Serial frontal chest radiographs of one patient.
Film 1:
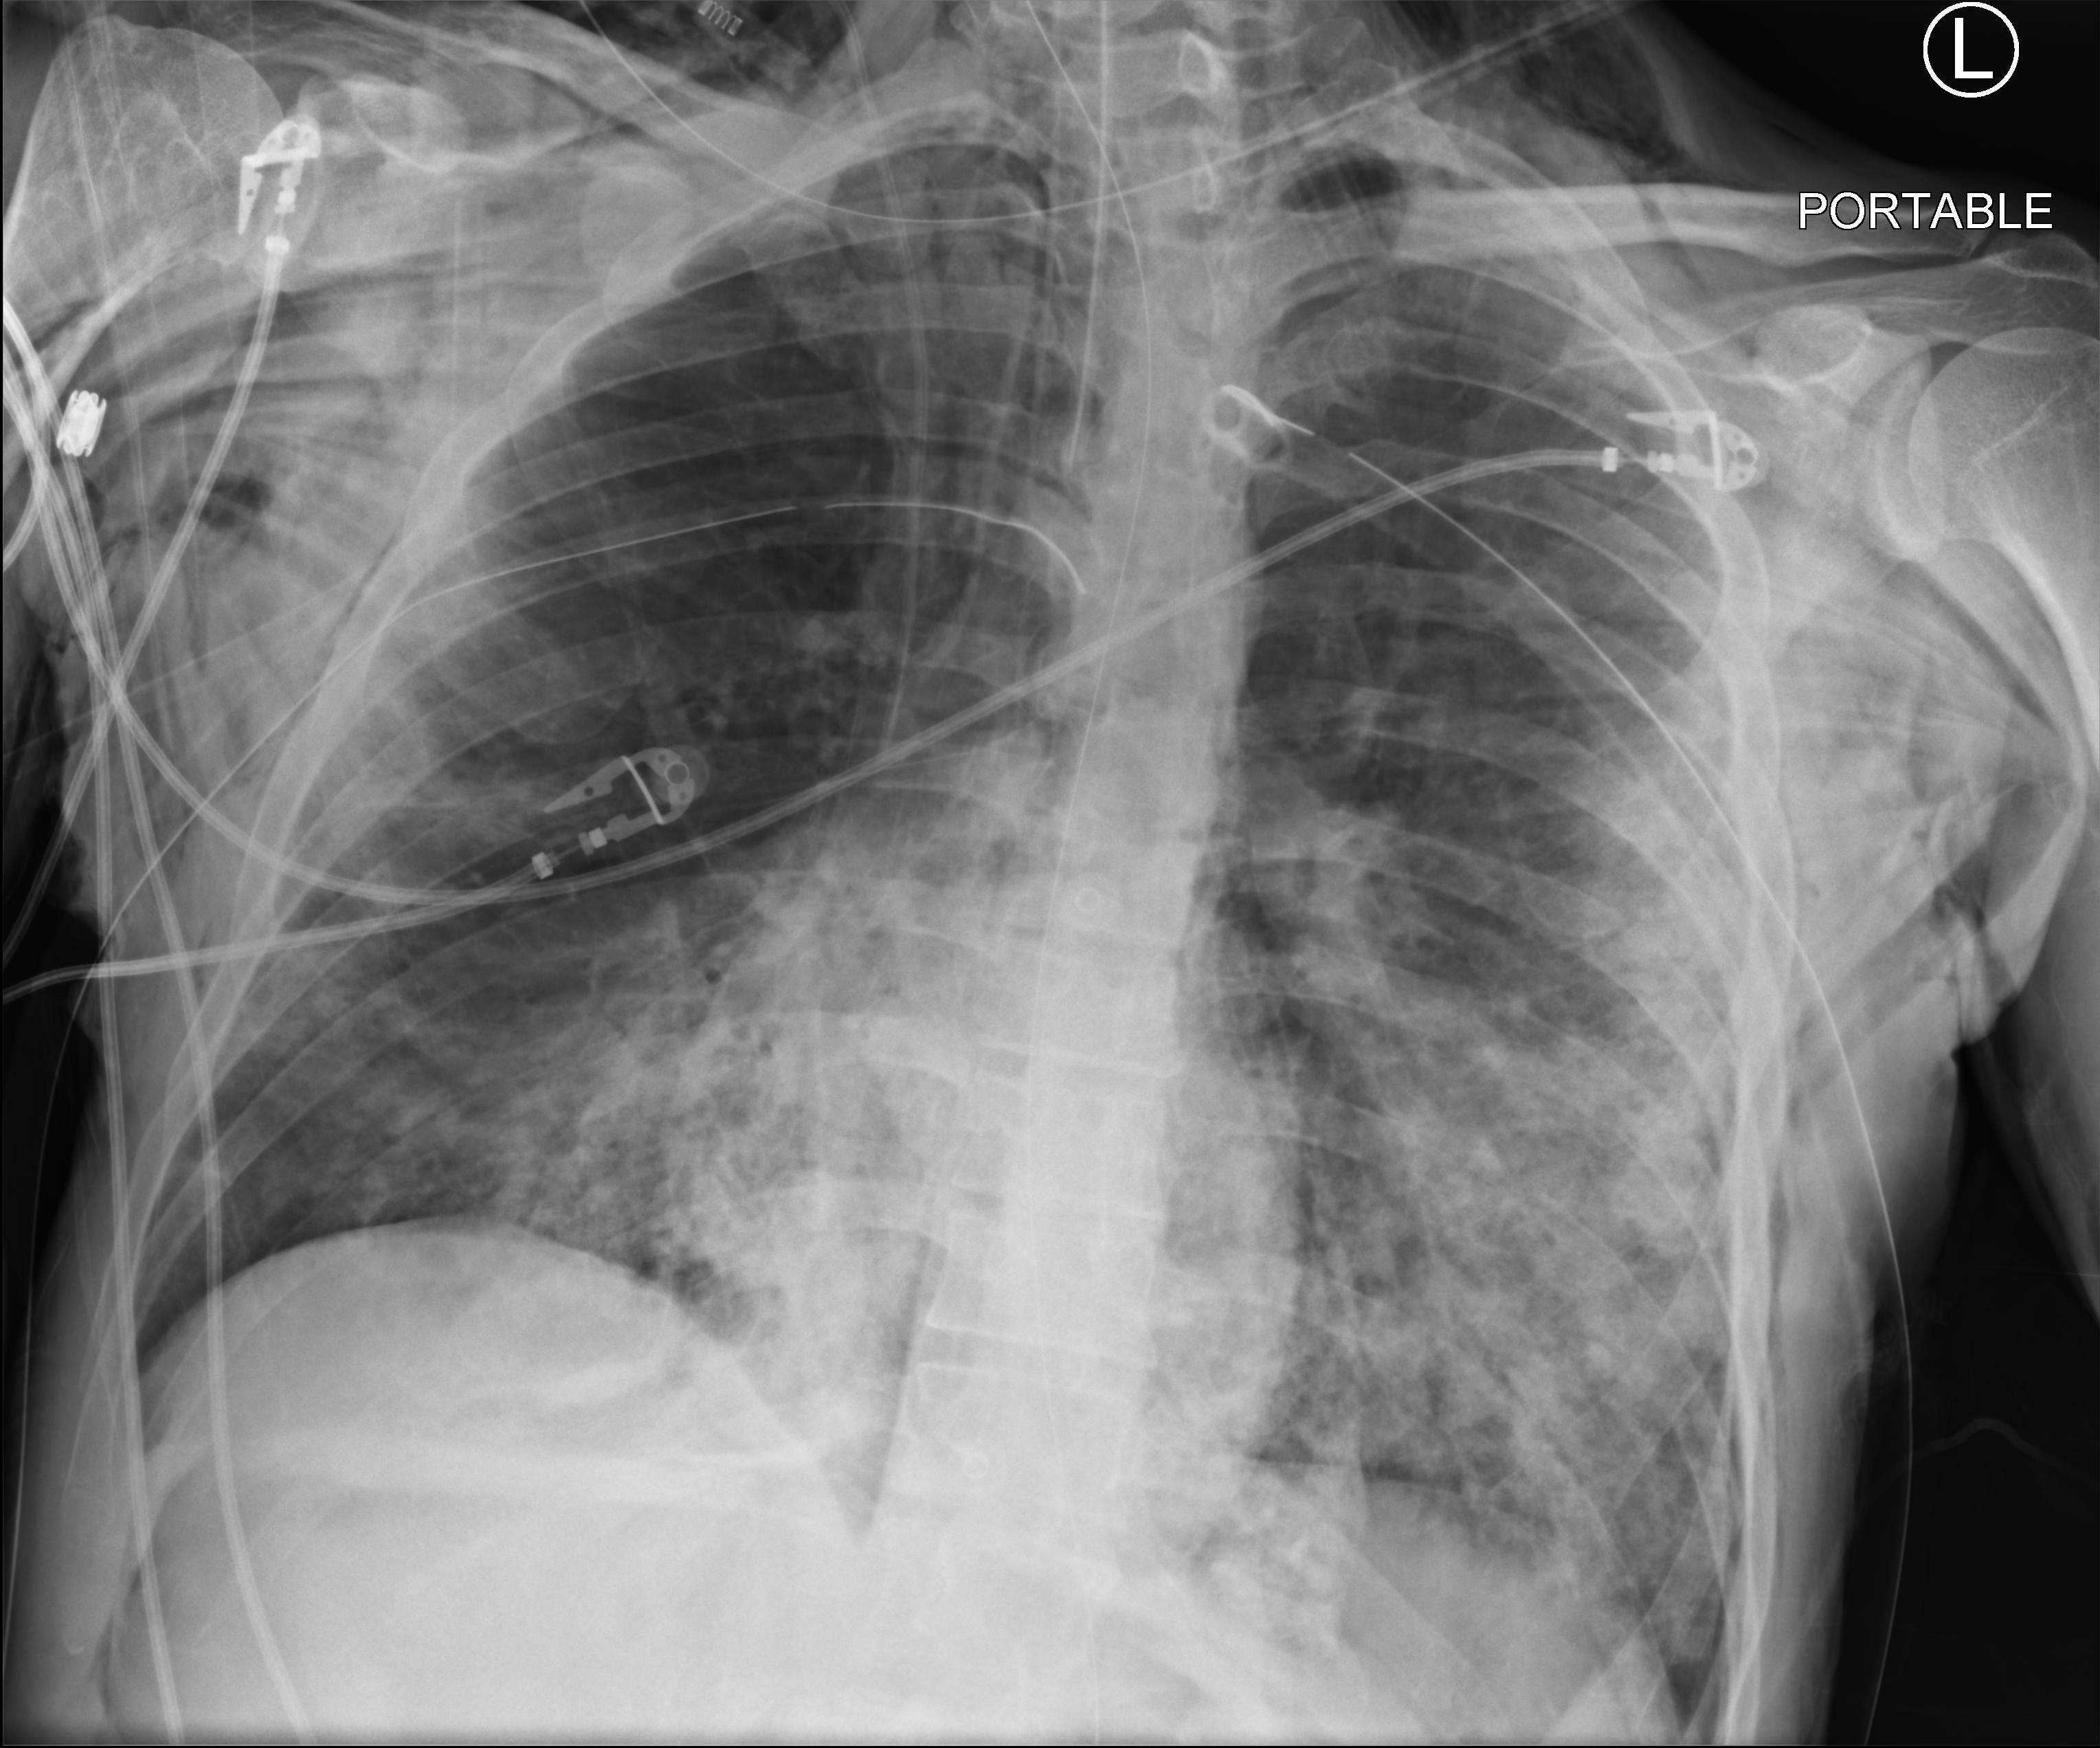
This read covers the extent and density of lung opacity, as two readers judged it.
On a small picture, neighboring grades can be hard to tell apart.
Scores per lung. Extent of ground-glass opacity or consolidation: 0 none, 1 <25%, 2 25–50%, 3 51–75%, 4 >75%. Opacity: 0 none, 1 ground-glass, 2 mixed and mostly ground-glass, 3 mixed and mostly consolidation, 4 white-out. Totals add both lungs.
{"reads": [{"right_extent": 2, "right_opacity": 1, "left_extent": 3, "left_opacity": 2}, {"right_extent": 1, "right_opacity": 2, "left_extent": 2, "left_opacity": 2}]}
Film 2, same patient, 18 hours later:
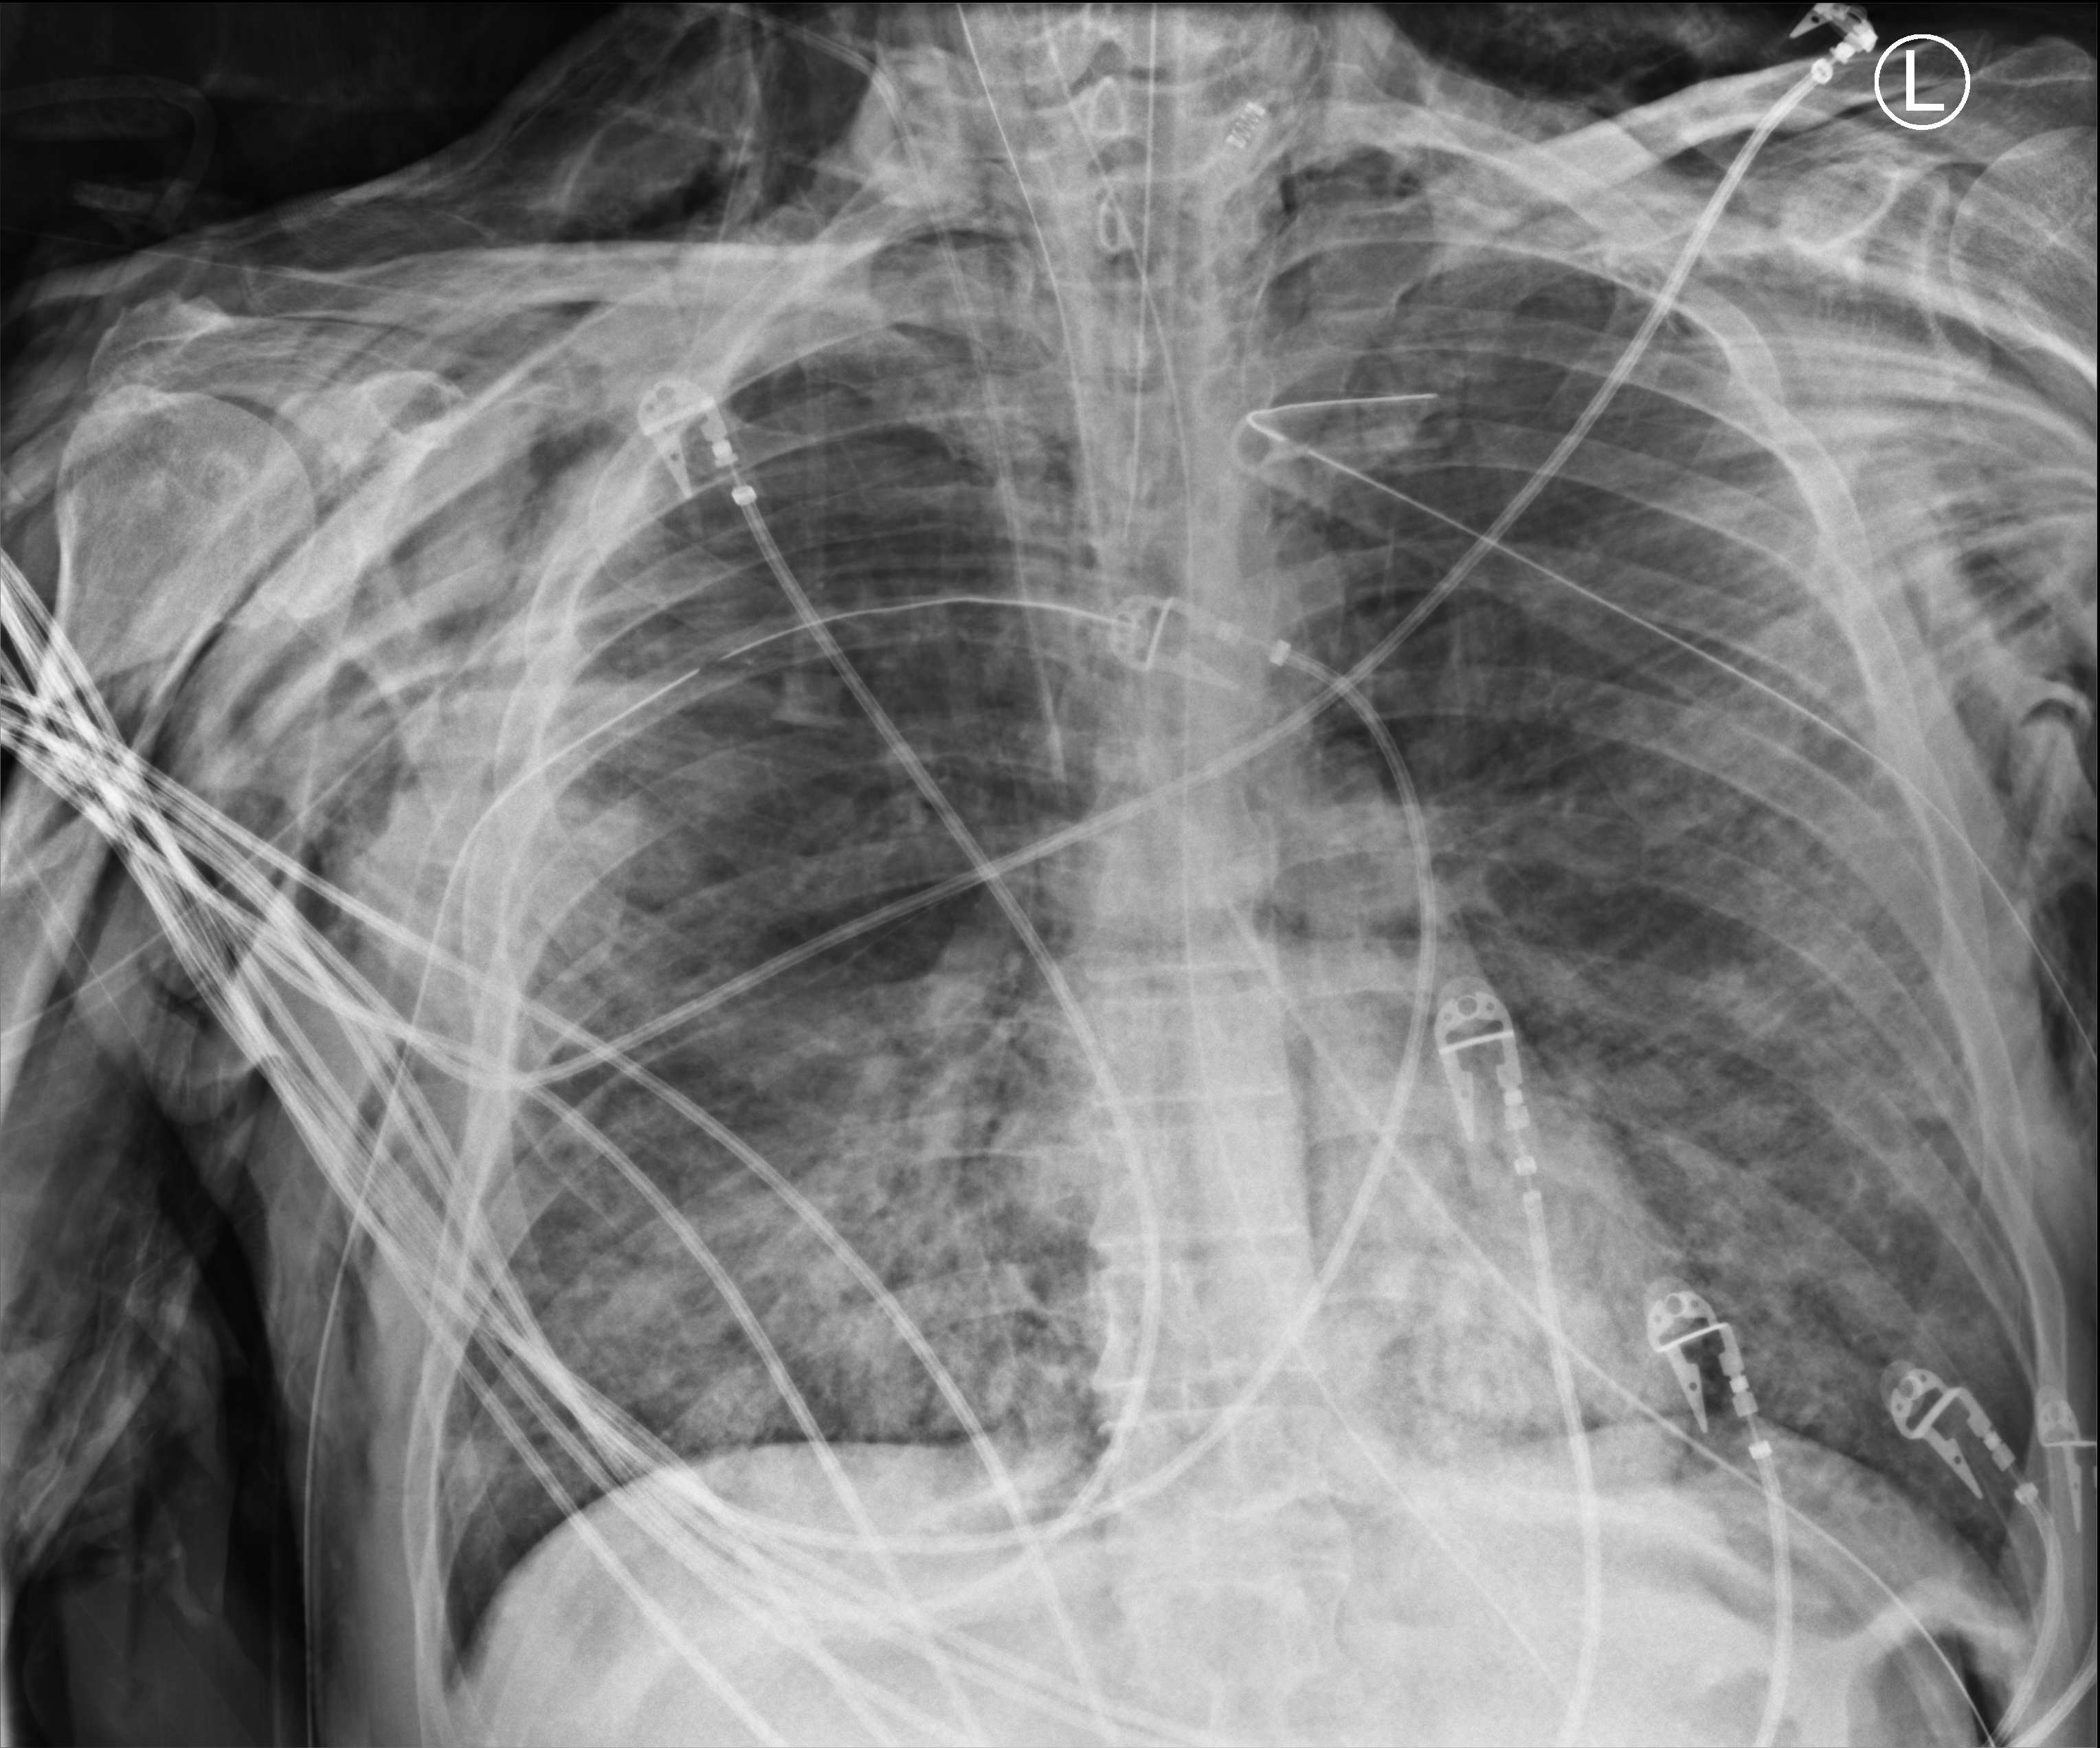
{"reads": [{"right_extent": 2, "right_opacity": 1, "left_extent": 2, "left_opacity": 2}, {"right_extent": 2, "right_opacity": 2, "left_extent": 2, "left_opacity": 2}]}
Mean total extent is 4 of 8 on both the first and the last film.